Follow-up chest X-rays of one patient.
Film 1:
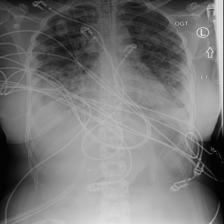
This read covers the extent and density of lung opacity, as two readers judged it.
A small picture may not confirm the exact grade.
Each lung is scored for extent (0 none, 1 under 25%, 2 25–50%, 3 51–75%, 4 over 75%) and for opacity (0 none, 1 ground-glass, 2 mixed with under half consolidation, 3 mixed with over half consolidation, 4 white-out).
Reader 1: extent right 2, left 3 (total 5); opacity right 3, left 3 (total 6).
Reader 2: extent right 2, left 3 (total 5); opacity right 2, left 2 (total 4).
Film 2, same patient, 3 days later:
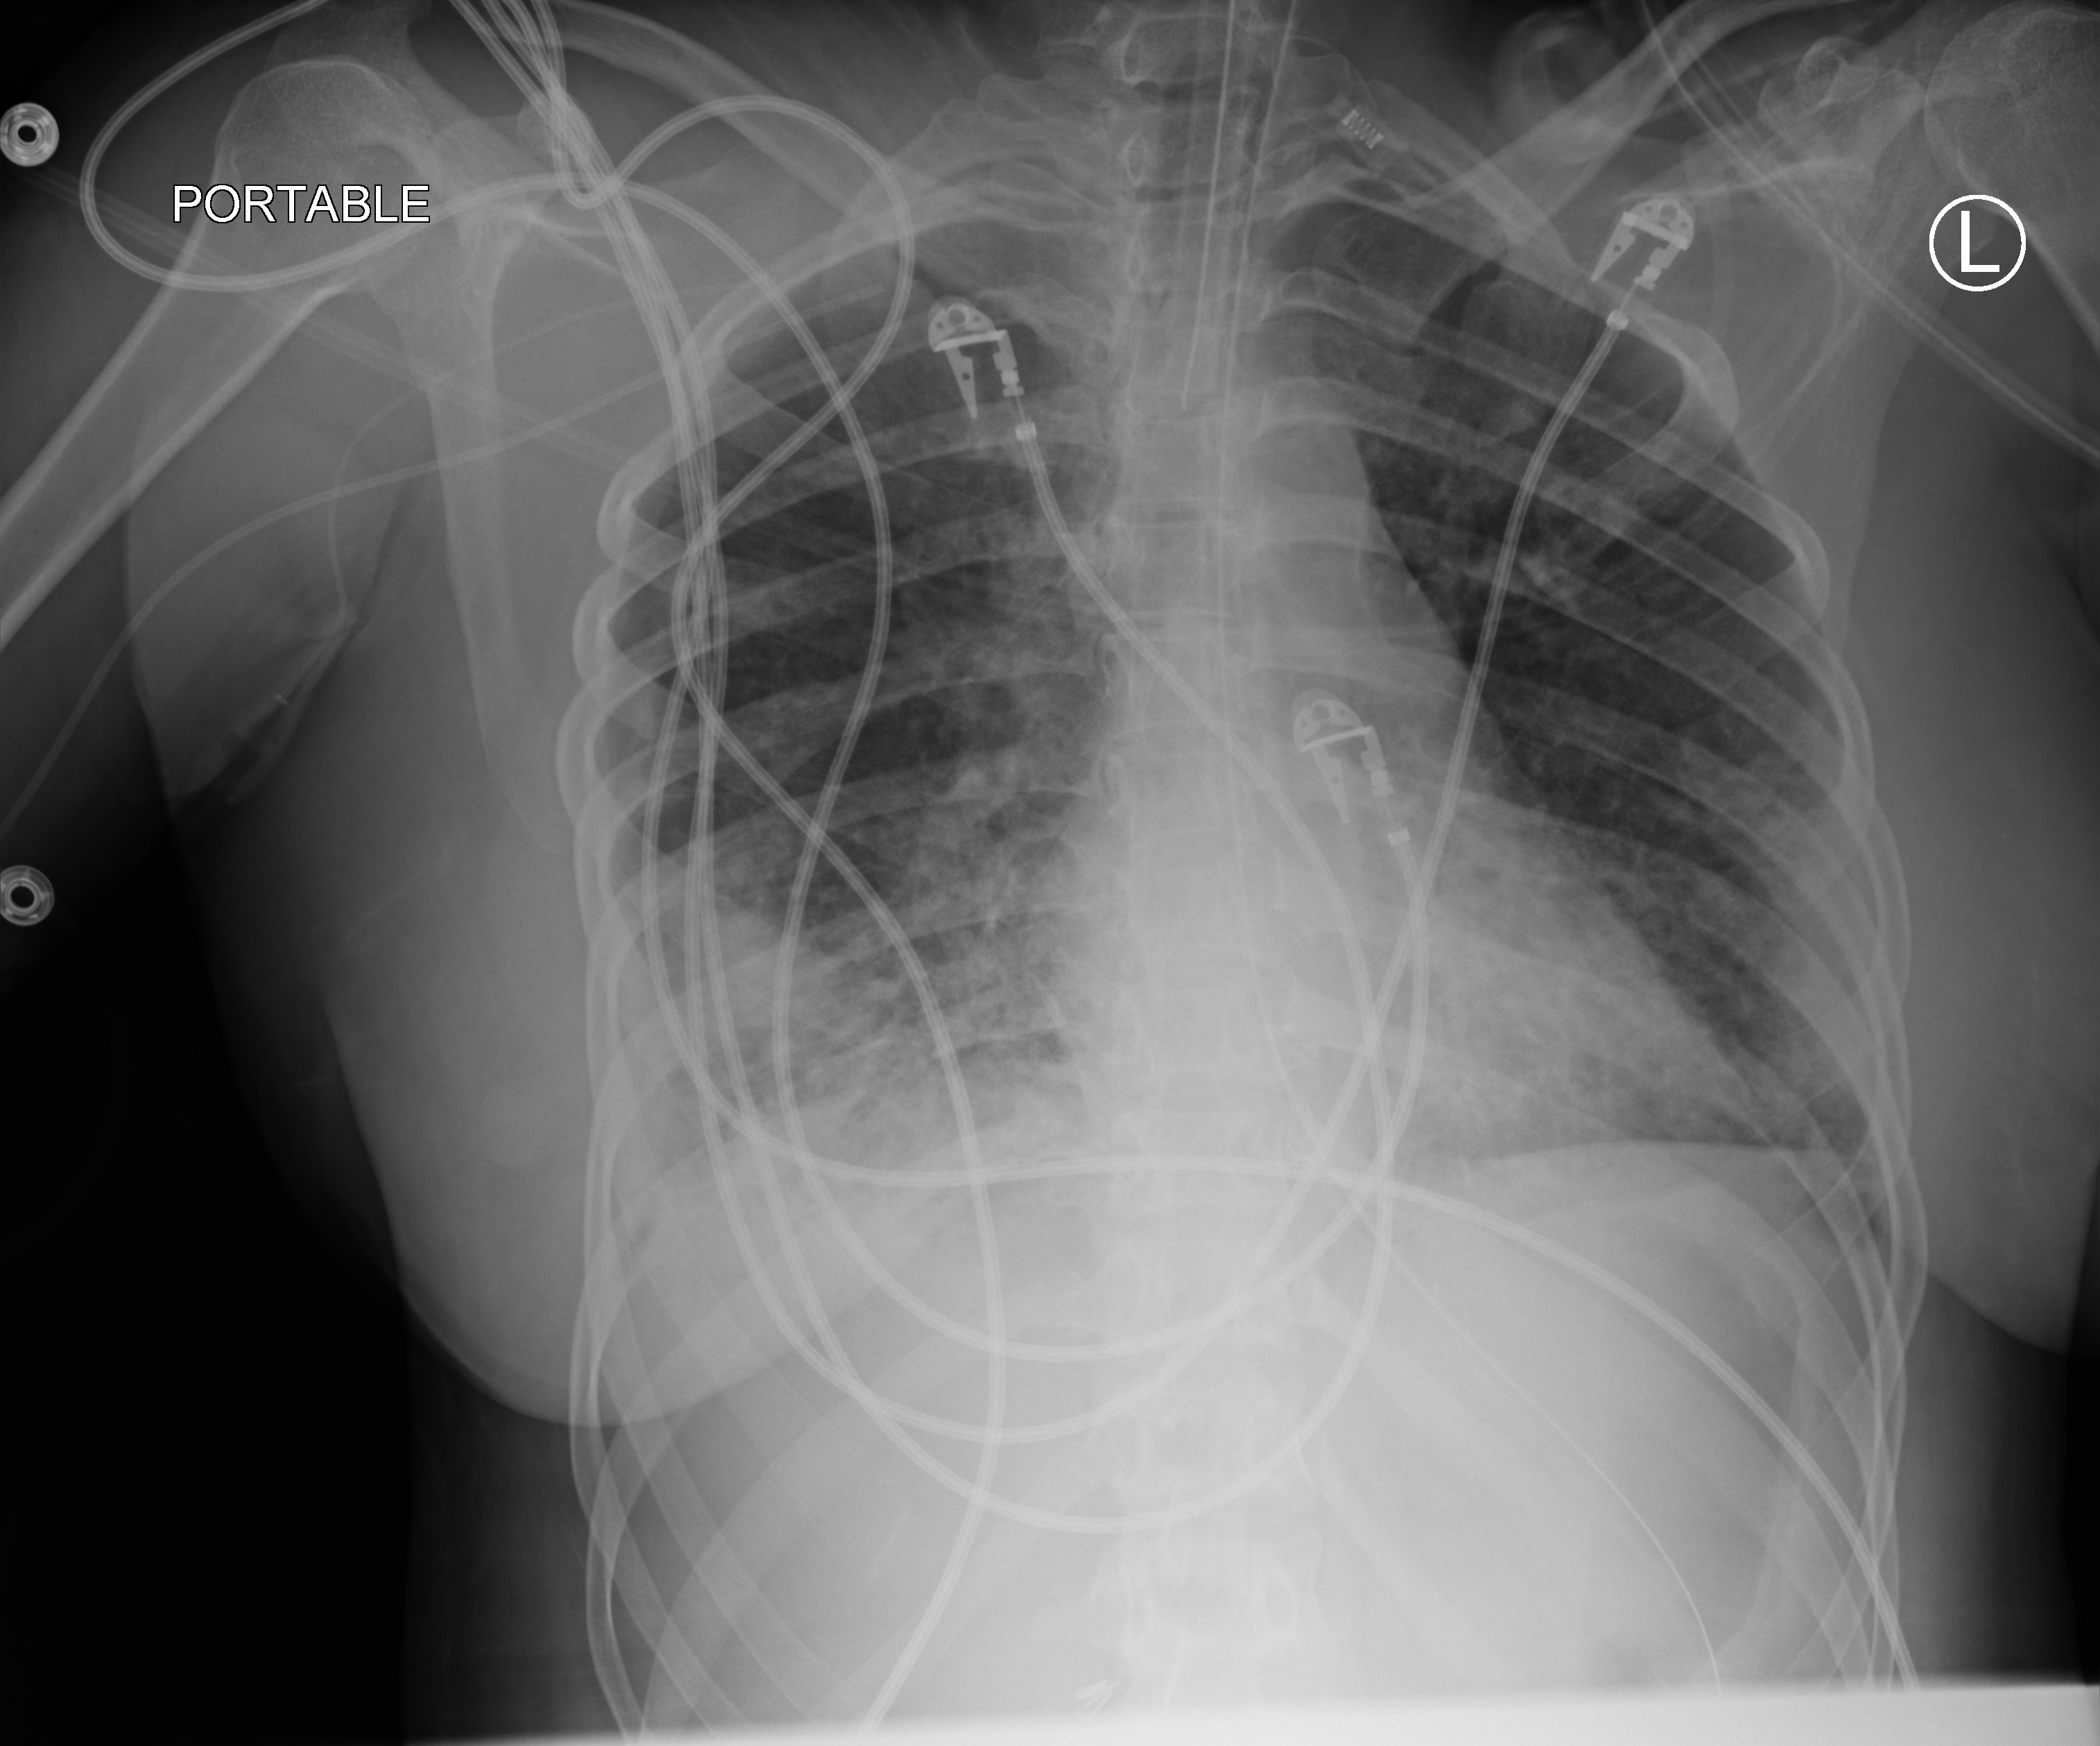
Reader 1: extent right 2, left 2 (total 4); opacity right 3, left 3 (total 6).
Reader 2: extent right 2, left 2 (total 4); opacity right 2, left 2 (total 4).
Mean total extent fell from 5 of 8 on the first film to 4 on the last.